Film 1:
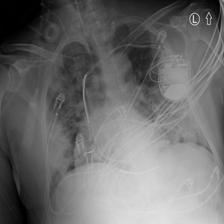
Frontal chest film.
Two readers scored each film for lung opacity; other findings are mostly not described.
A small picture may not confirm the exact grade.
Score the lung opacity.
Right lung: mixed opacity, mostly consolidation, involving 51–100% (readers differ). Left lung: mixed opacity, mostly consolidation, involving 51–75%.
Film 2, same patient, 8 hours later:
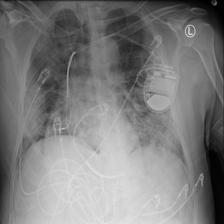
Right lung: mixed opacity, mostly consolidation, involving over 75%. Left lung: mixed opacity, mostly consolidation, involving 51–75%.
Mean total extent rose from 6.5 of 8 on the first film to 7 on the last.